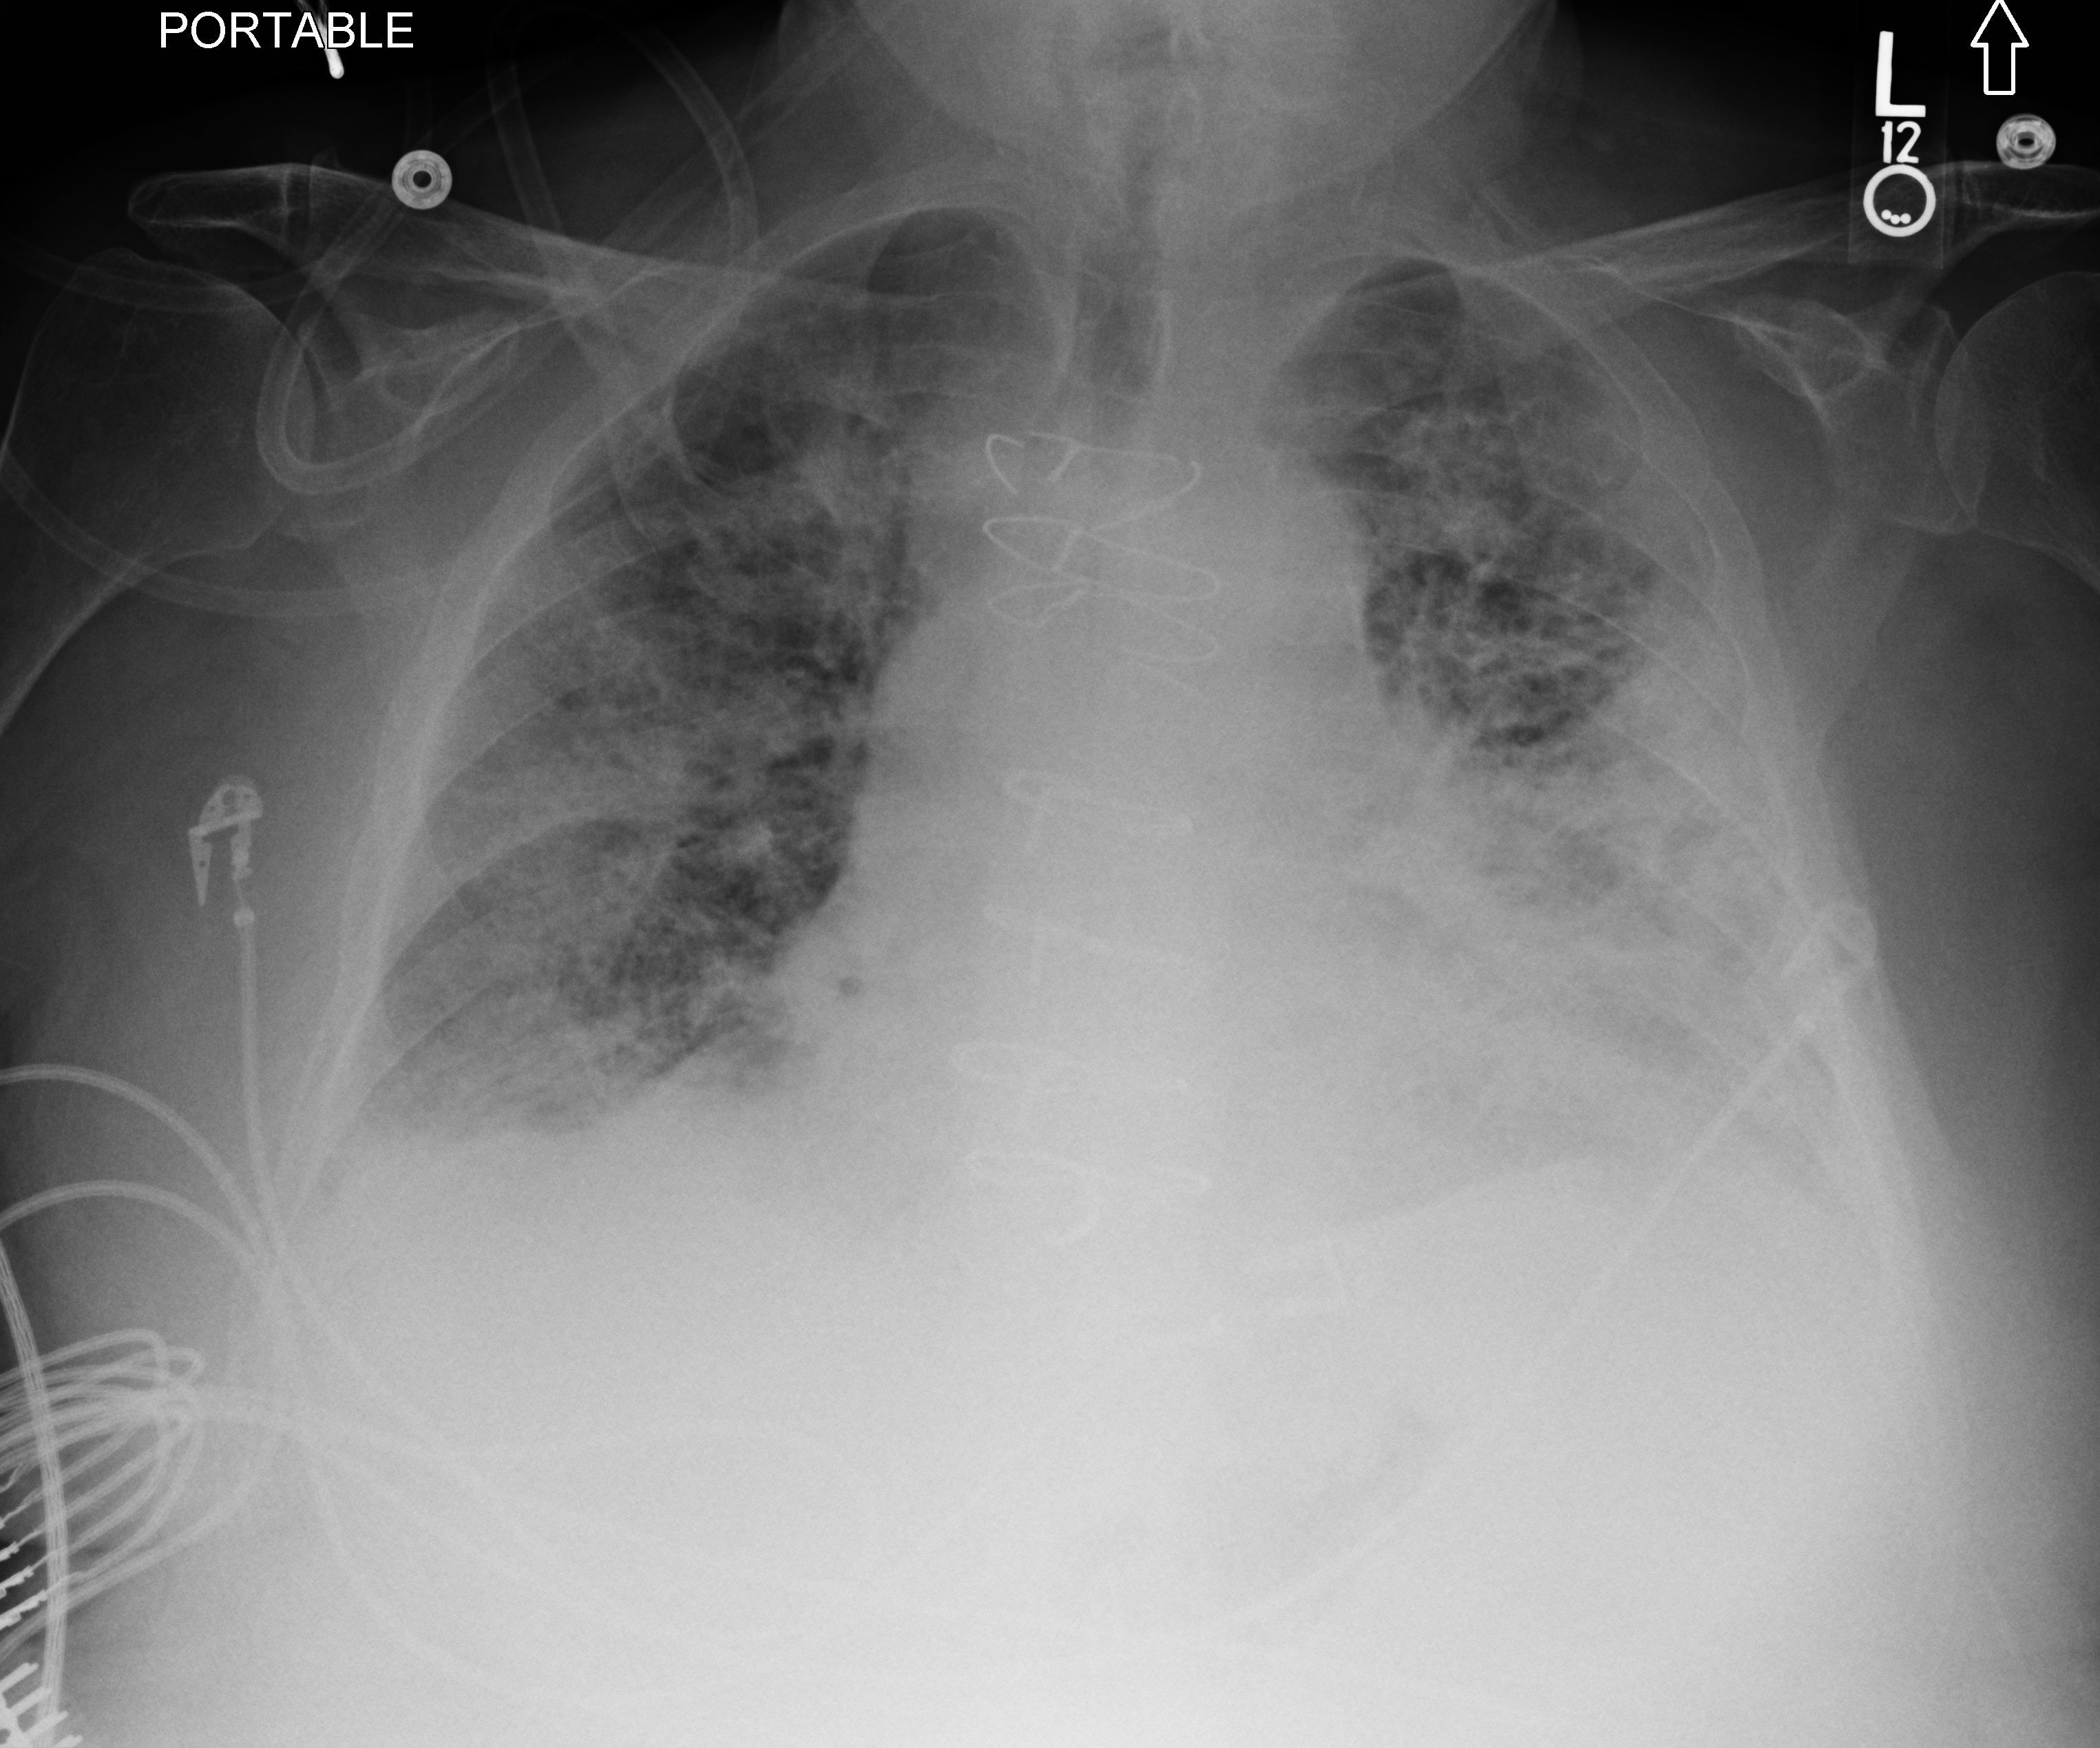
Frontal chest film.
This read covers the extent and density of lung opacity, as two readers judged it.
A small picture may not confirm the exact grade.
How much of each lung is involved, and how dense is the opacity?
Right lung: mixed opacity, mostly ground-glass, involving 51–75%. Left lung: mixed opacity, mostly consolidation, involving 51–75%.